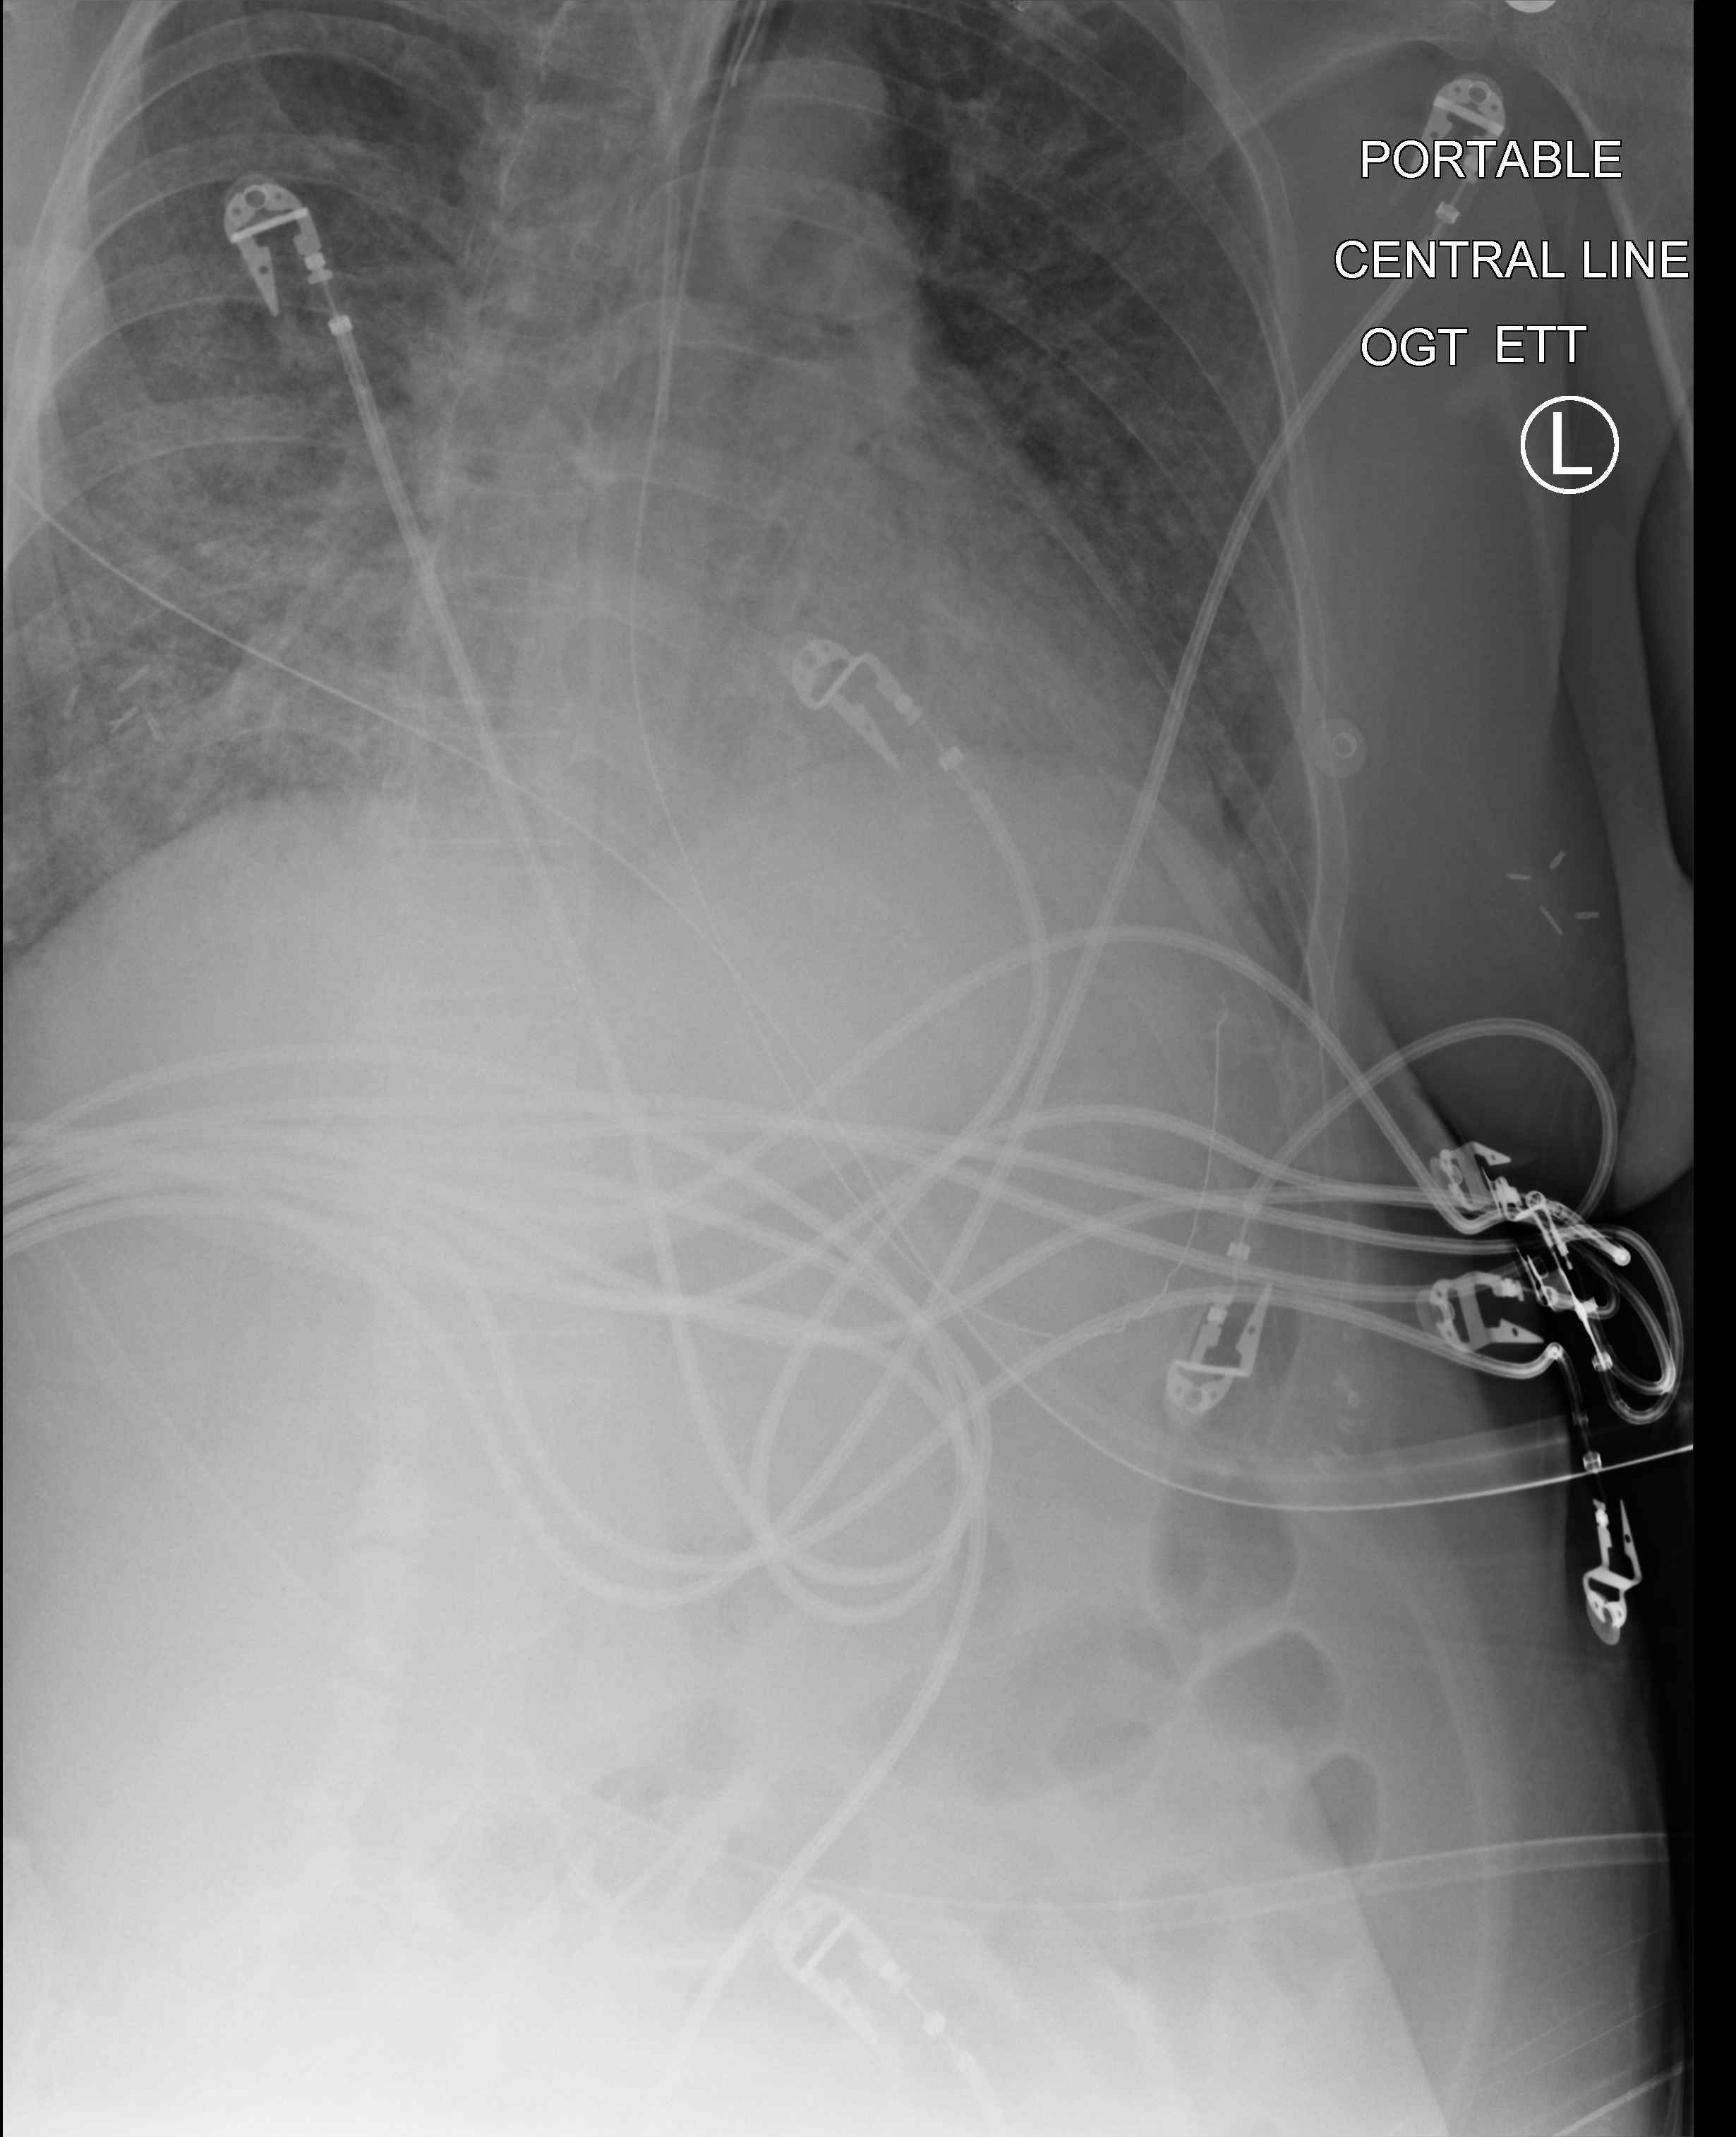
Chest X-ray, frontal view.
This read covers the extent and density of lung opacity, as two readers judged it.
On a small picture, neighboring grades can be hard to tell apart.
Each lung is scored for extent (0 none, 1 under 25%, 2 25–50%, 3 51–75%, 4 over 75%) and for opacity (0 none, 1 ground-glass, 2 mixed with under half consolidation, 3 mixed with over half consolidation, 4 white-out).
Reader 1: extent right 3, left 2 (total 5); opacity right 1, left 1 (total 2).
Reader 2: extent right 3, left 2 (total 5); opacity right 1, left 1 (total 2).